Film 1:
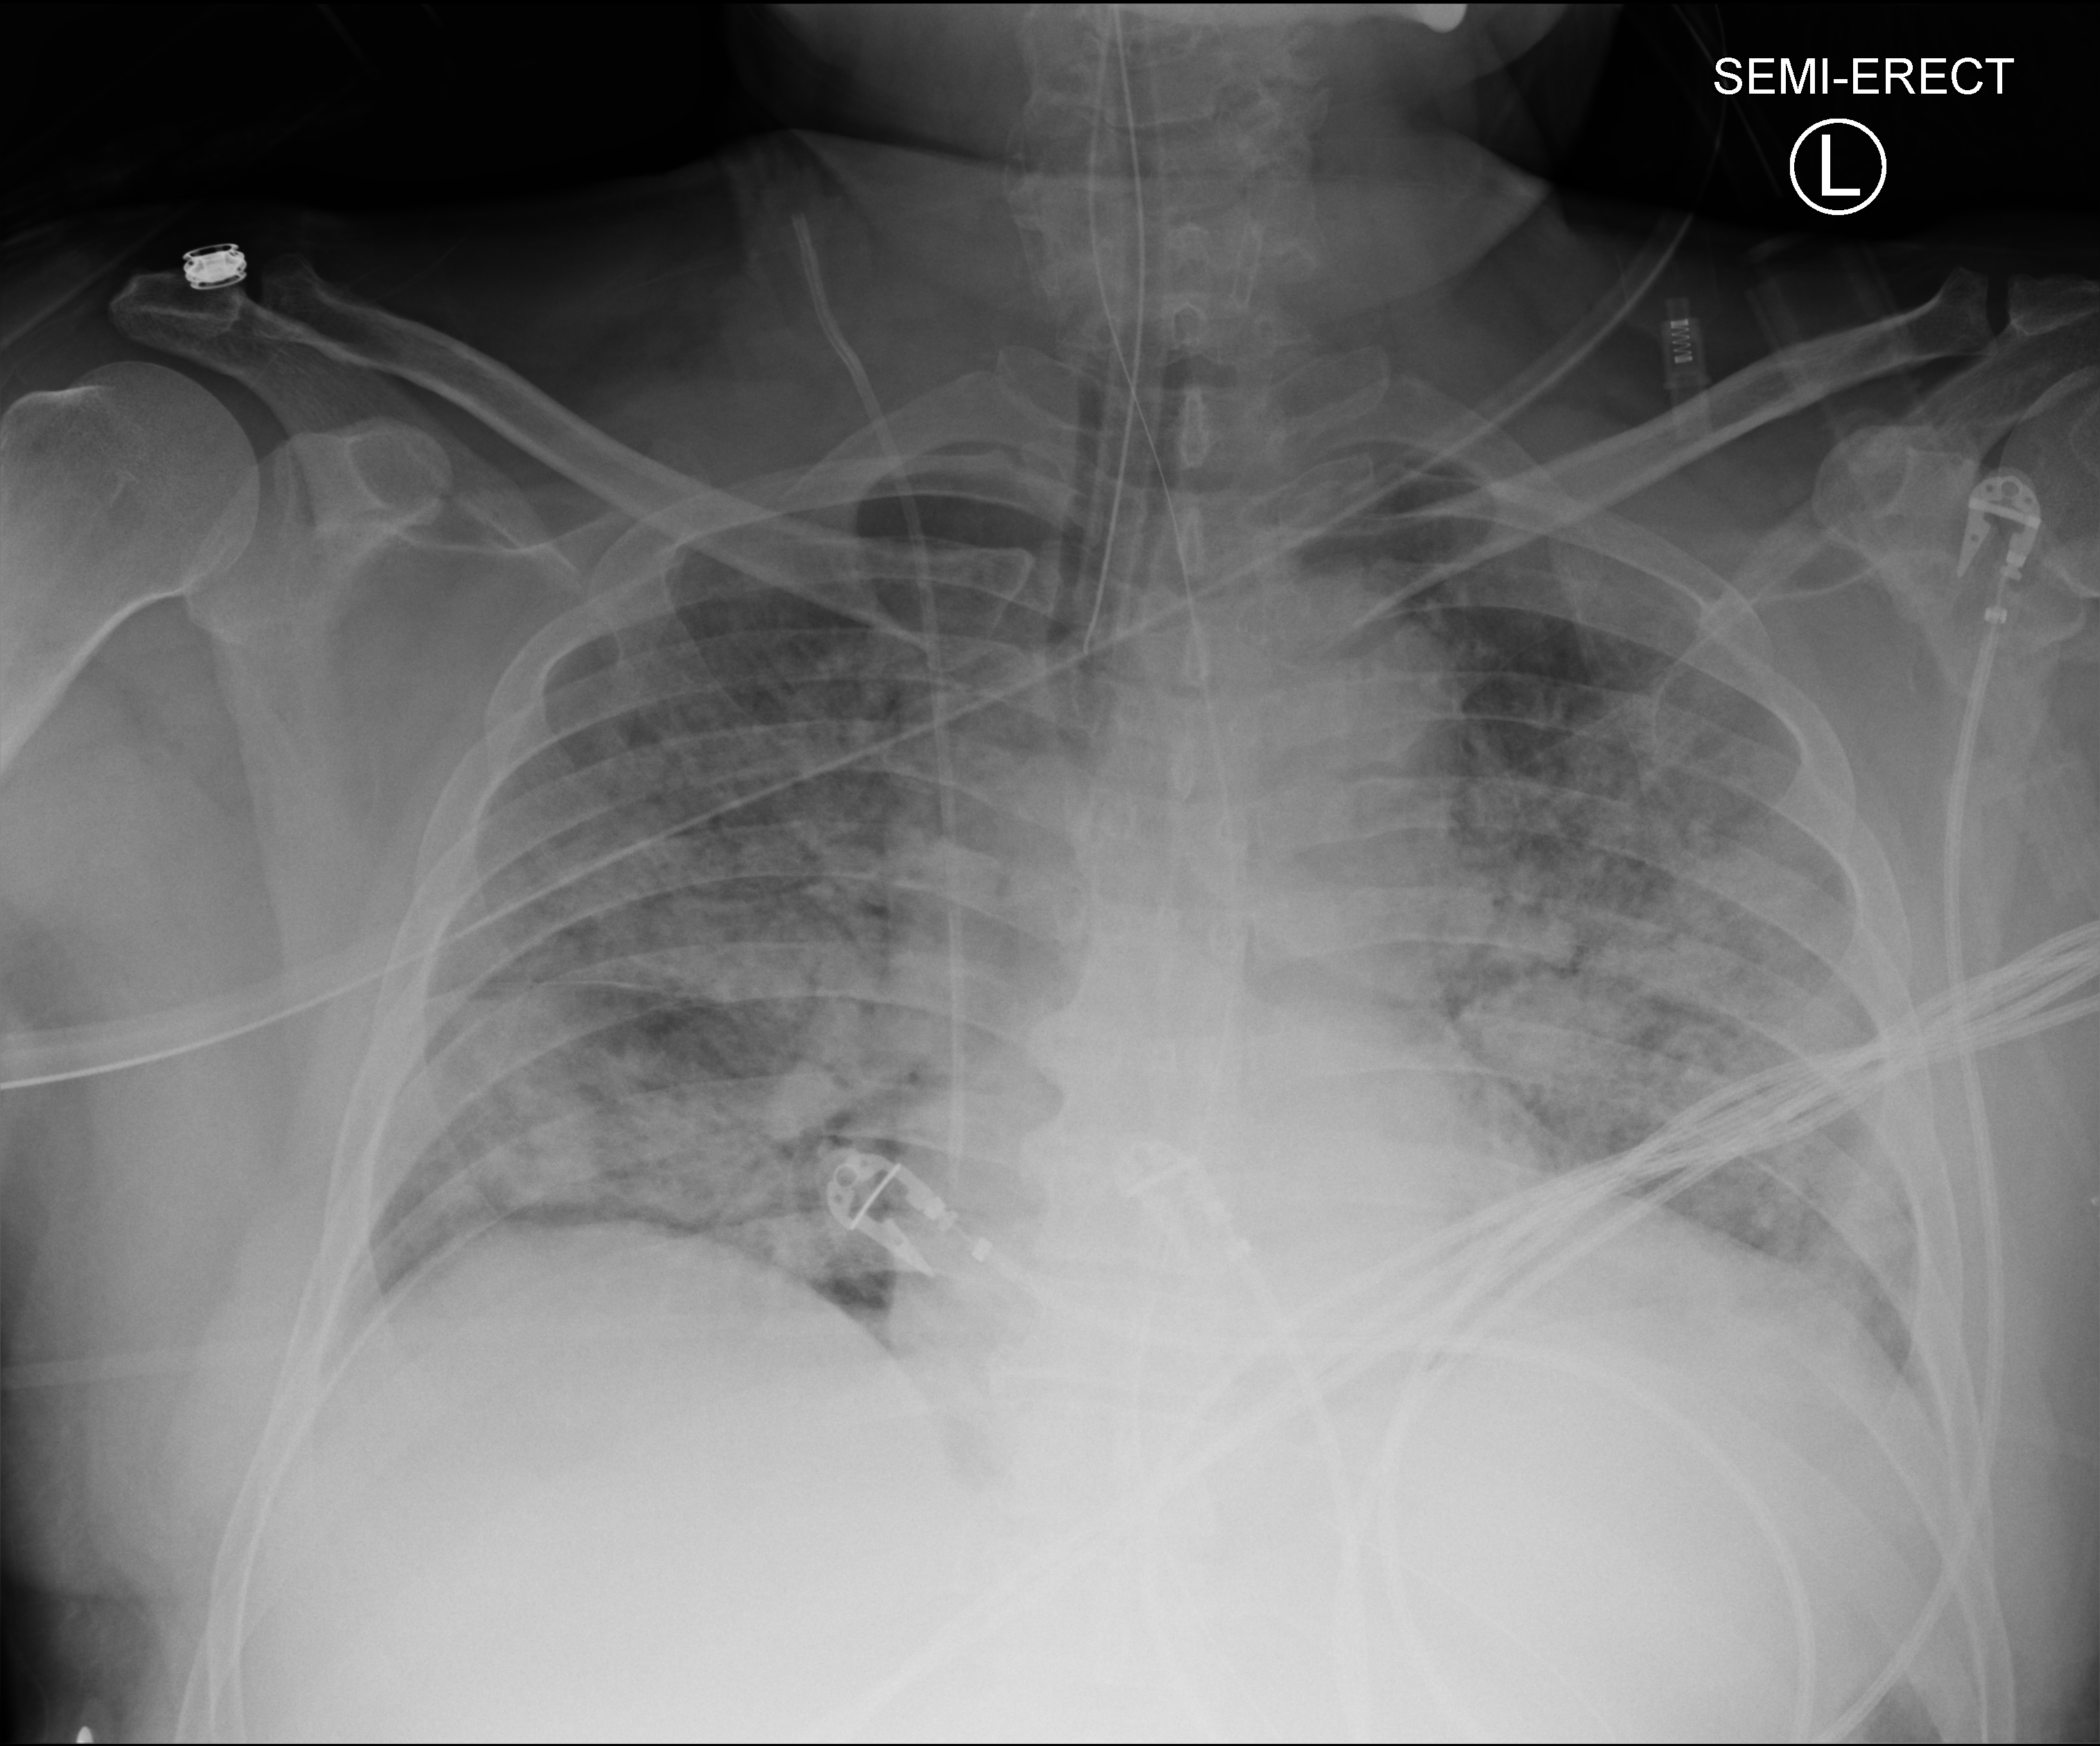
Frontal chest radiograph.
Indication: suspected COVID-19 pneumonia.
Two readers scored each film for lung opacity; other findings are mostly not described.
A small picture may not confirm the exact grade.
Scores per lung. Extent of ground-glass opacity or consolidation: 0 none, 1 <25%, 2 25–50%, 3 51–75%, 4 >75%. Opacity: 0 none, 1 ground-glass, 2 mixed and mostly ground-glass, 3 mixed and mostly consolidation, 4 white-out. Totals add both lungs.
{"reads": [{"right_extent": 4, "right_opacity": 3, "left_extent": 4, "left_opacity": 3}, {"right_extent": 4, "right_opacity": 3, "left_extent": 4, "left_opacity": 3}]}
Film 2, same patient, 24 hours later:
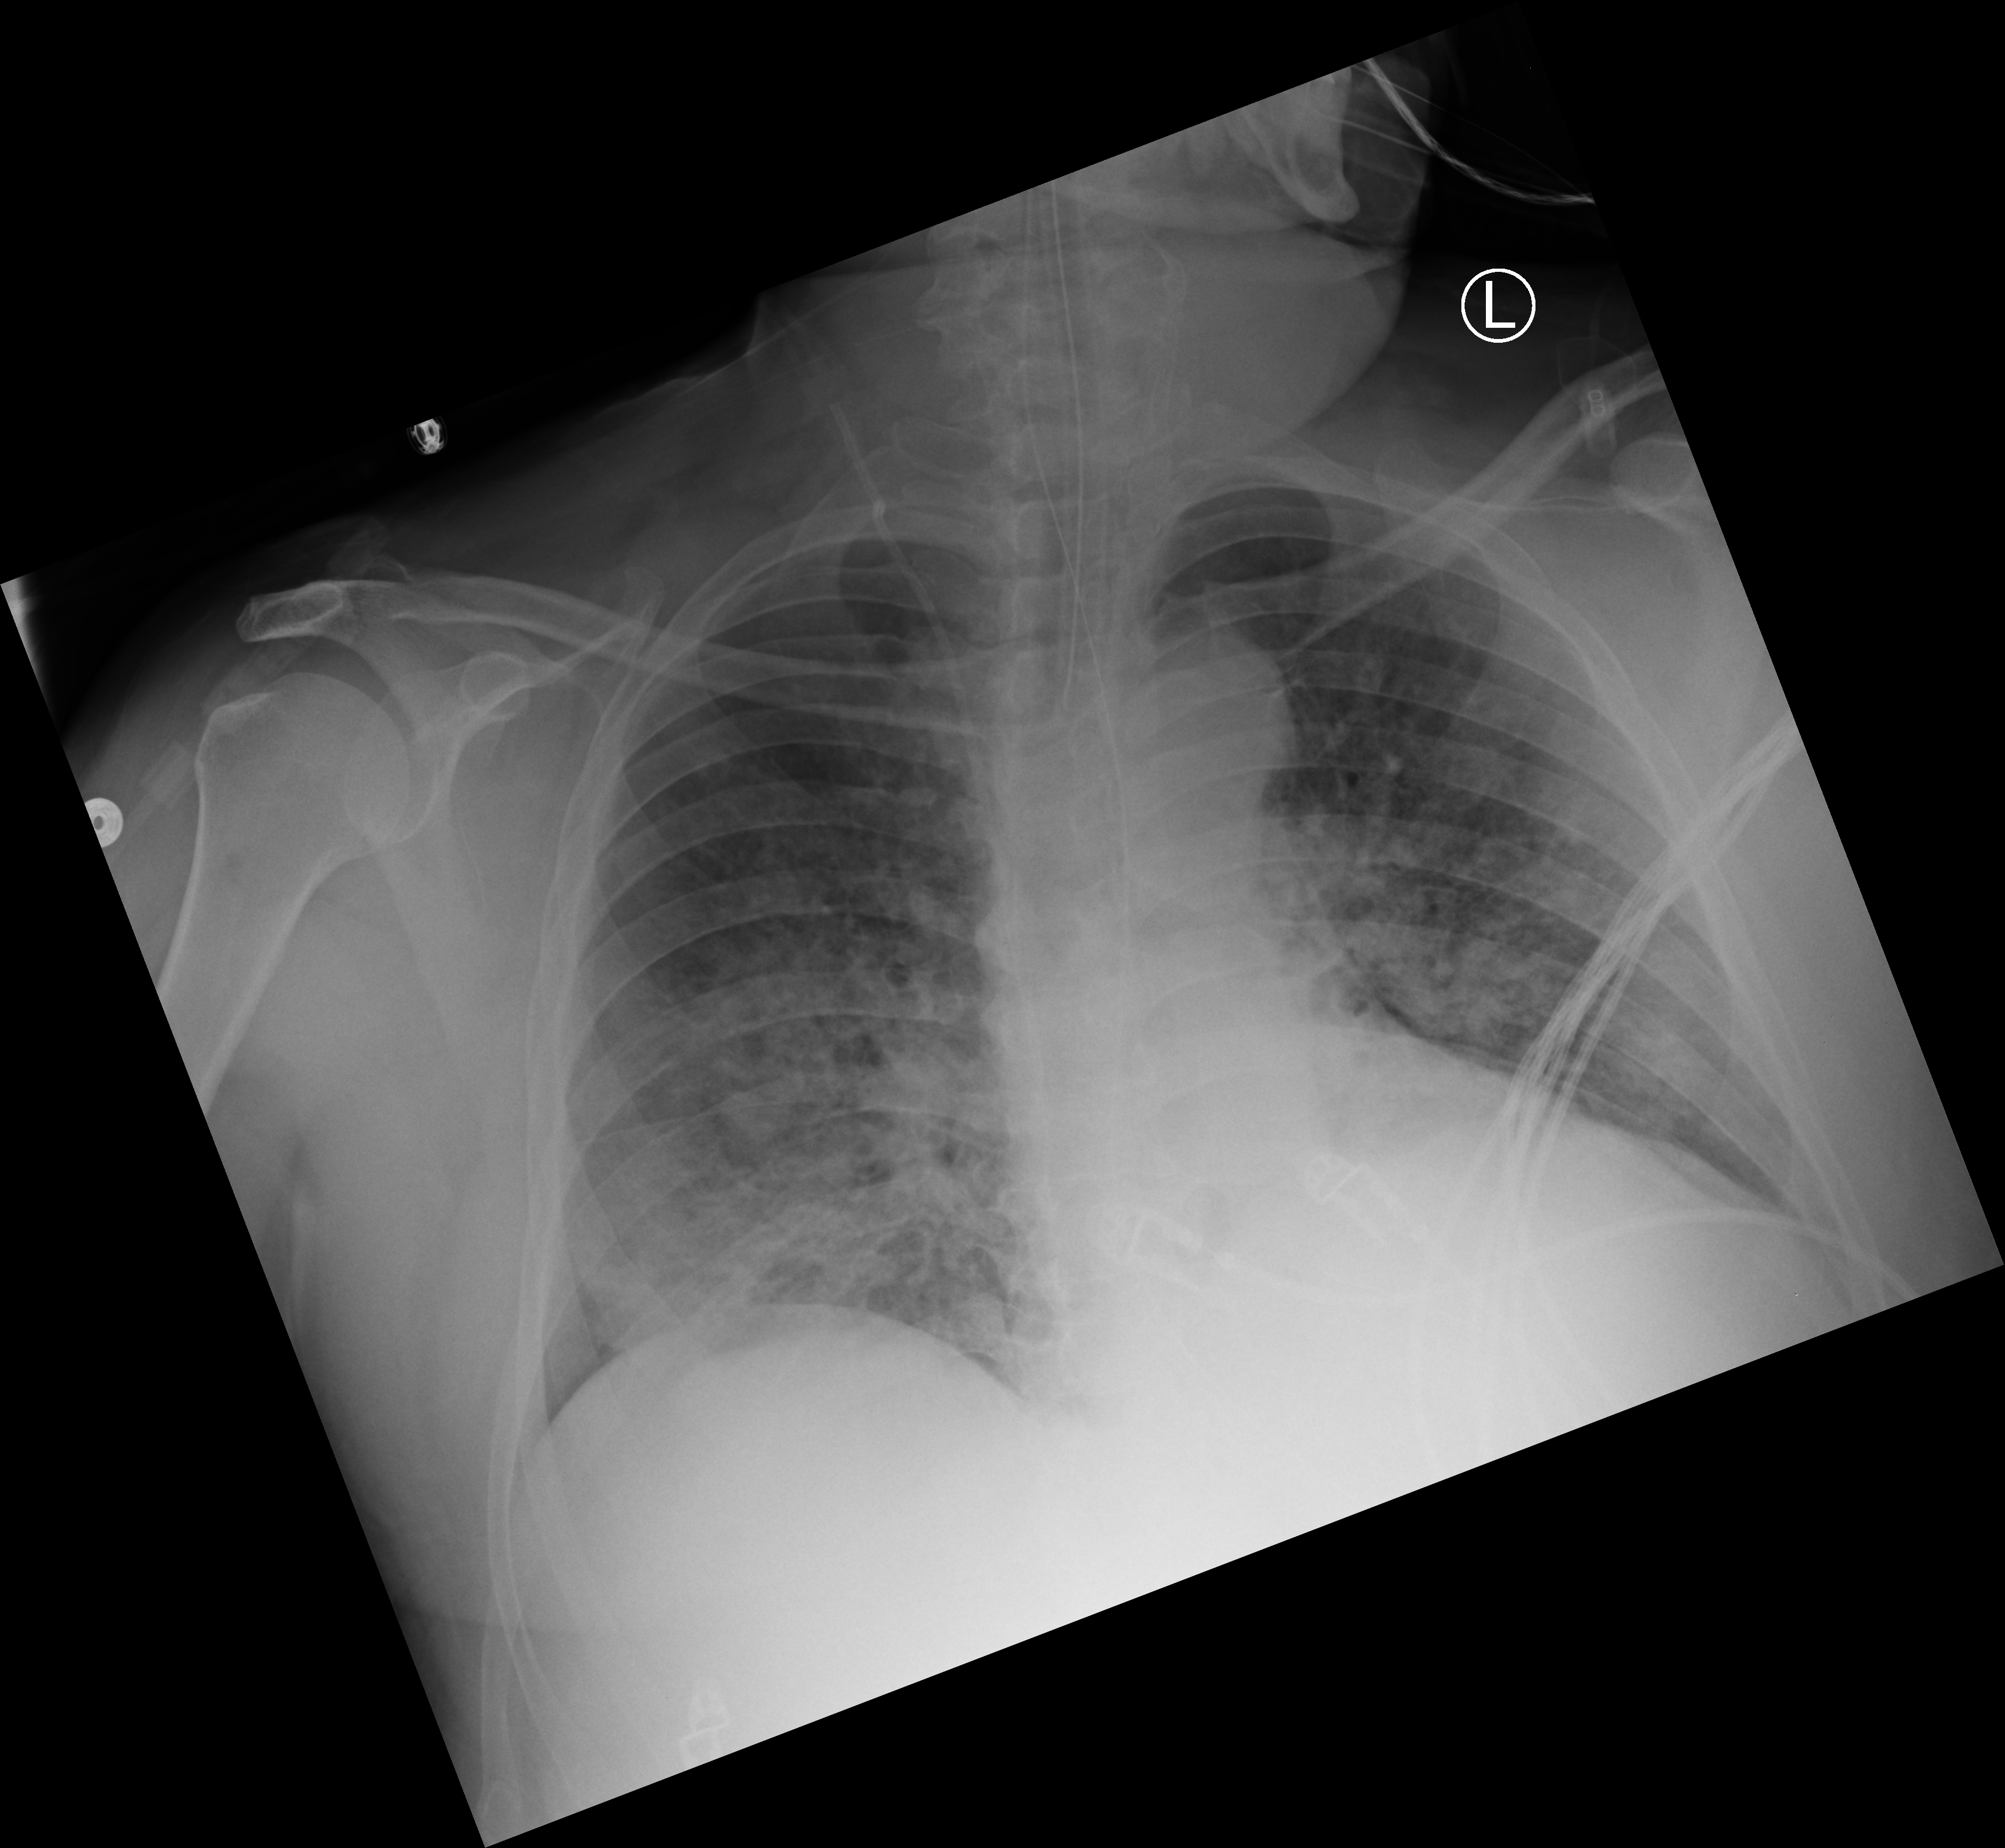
{"reads": [{"right_extent": 3, "right_opacity": 2, "left_extent": 3, "left_opacity": 2}, {"right_extent": 4, "right_opacity": 2, "left_extent": 4, "left_opacity": 2}]}
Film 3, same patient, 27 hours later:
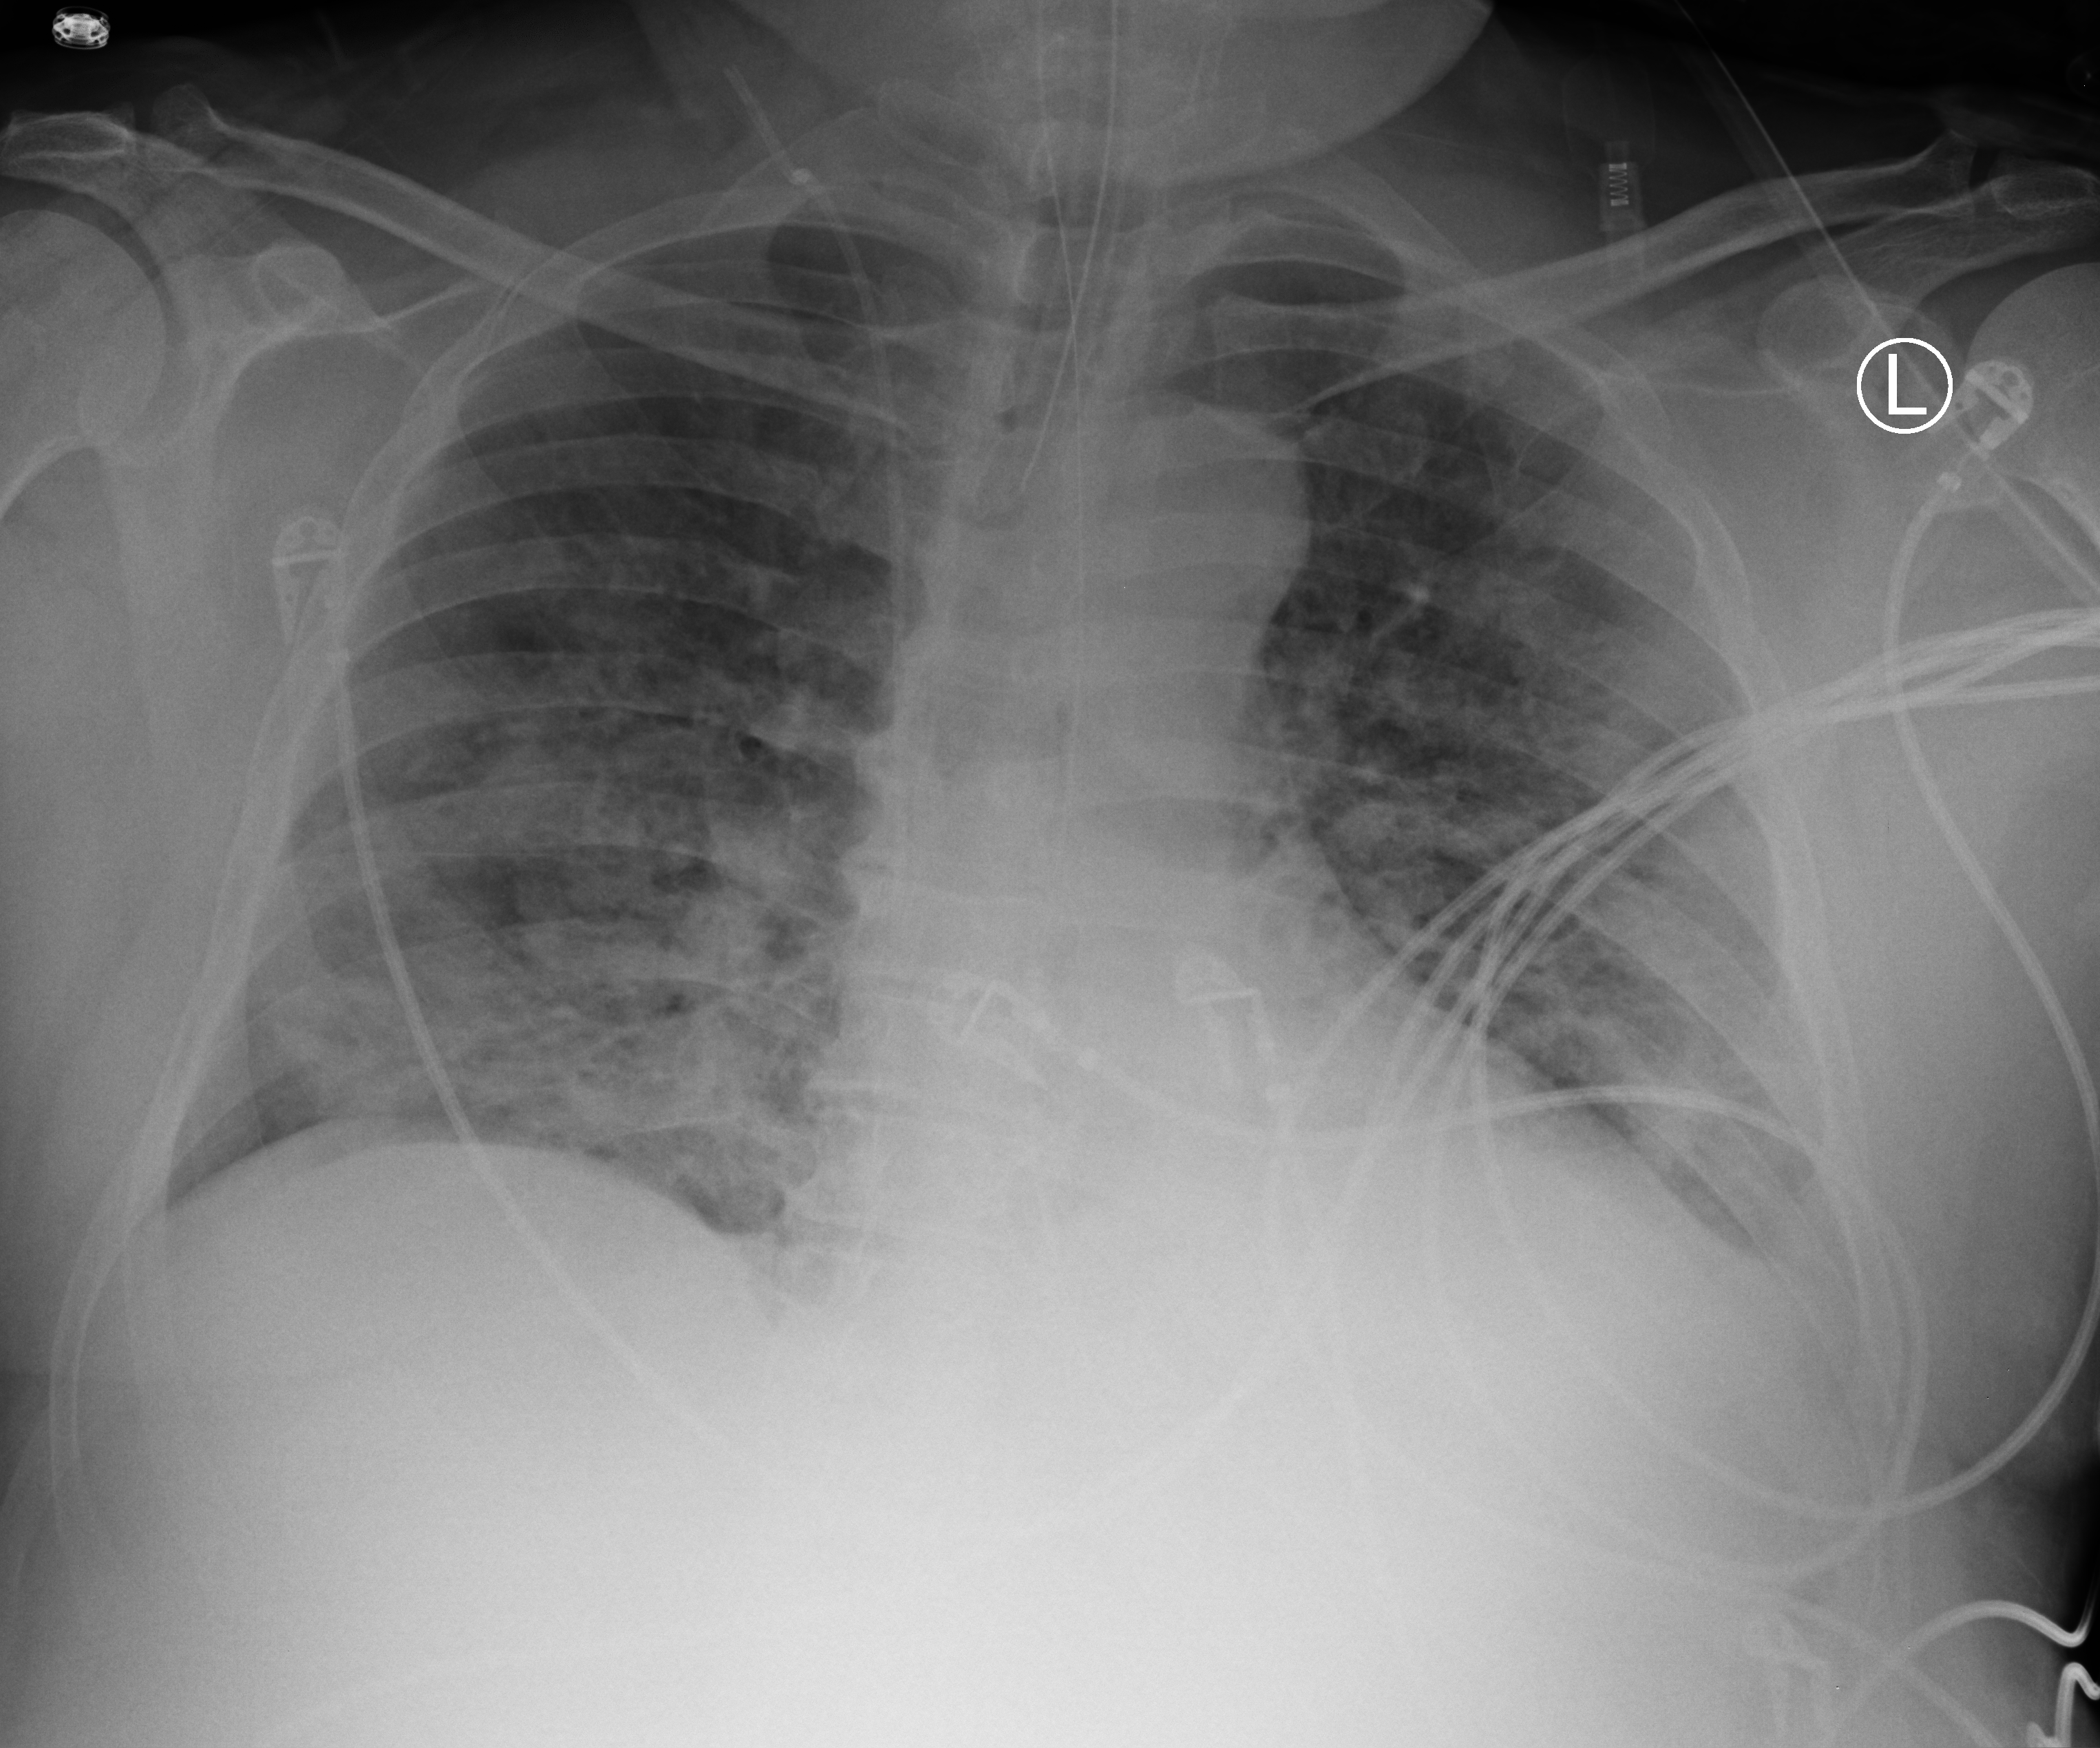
{"reads": [{"right_extent": 3, "right_opacity": 2, "left_extent": 3, "left_opacity": 2}, {"right_extent": 4, "right_opacity": 2, "left_extent": 4, "left_opacity": 2}]}
Mean total extent fell from 8 of 8 on the first film to 7 on the last.